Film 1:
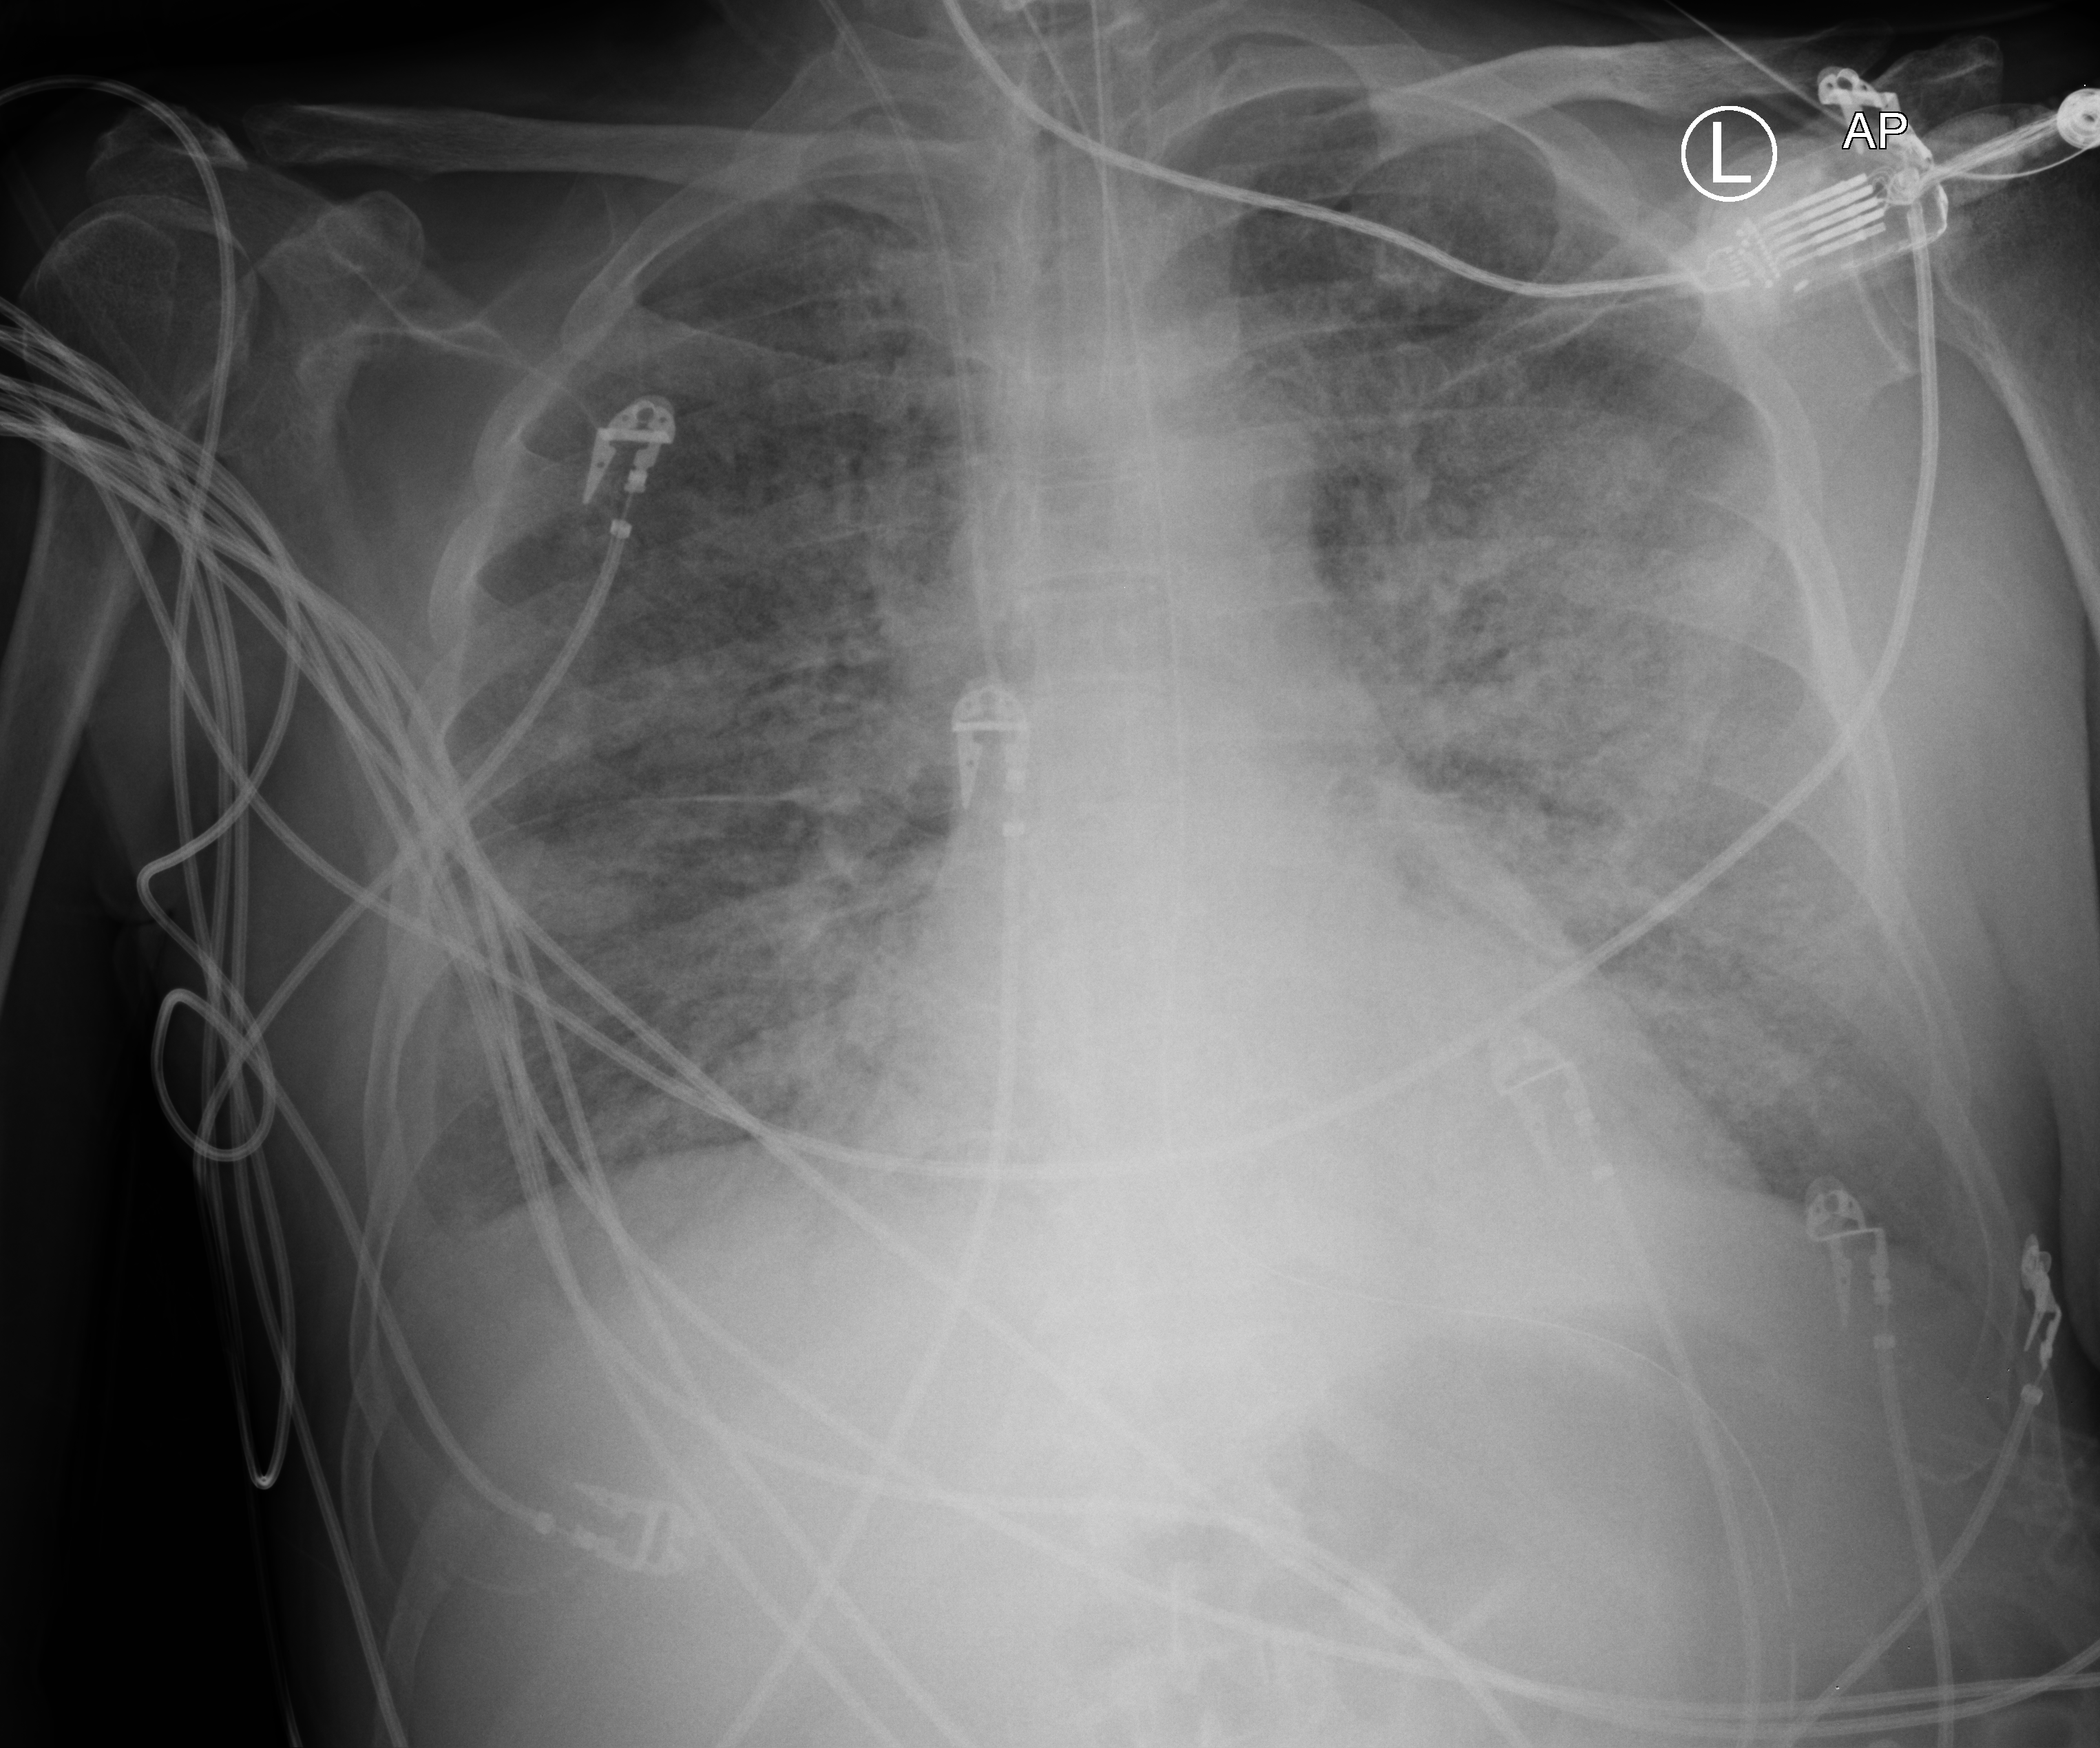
Chest X-ray, frontal view.
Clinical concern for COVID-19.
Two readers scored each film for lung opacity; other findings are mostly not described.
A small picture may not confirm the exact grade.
Right lung: mixed opacity, mostly ground-glass, involving over 75%. Left lung: mixed opacity, mostly consolidation, involving over 75%.
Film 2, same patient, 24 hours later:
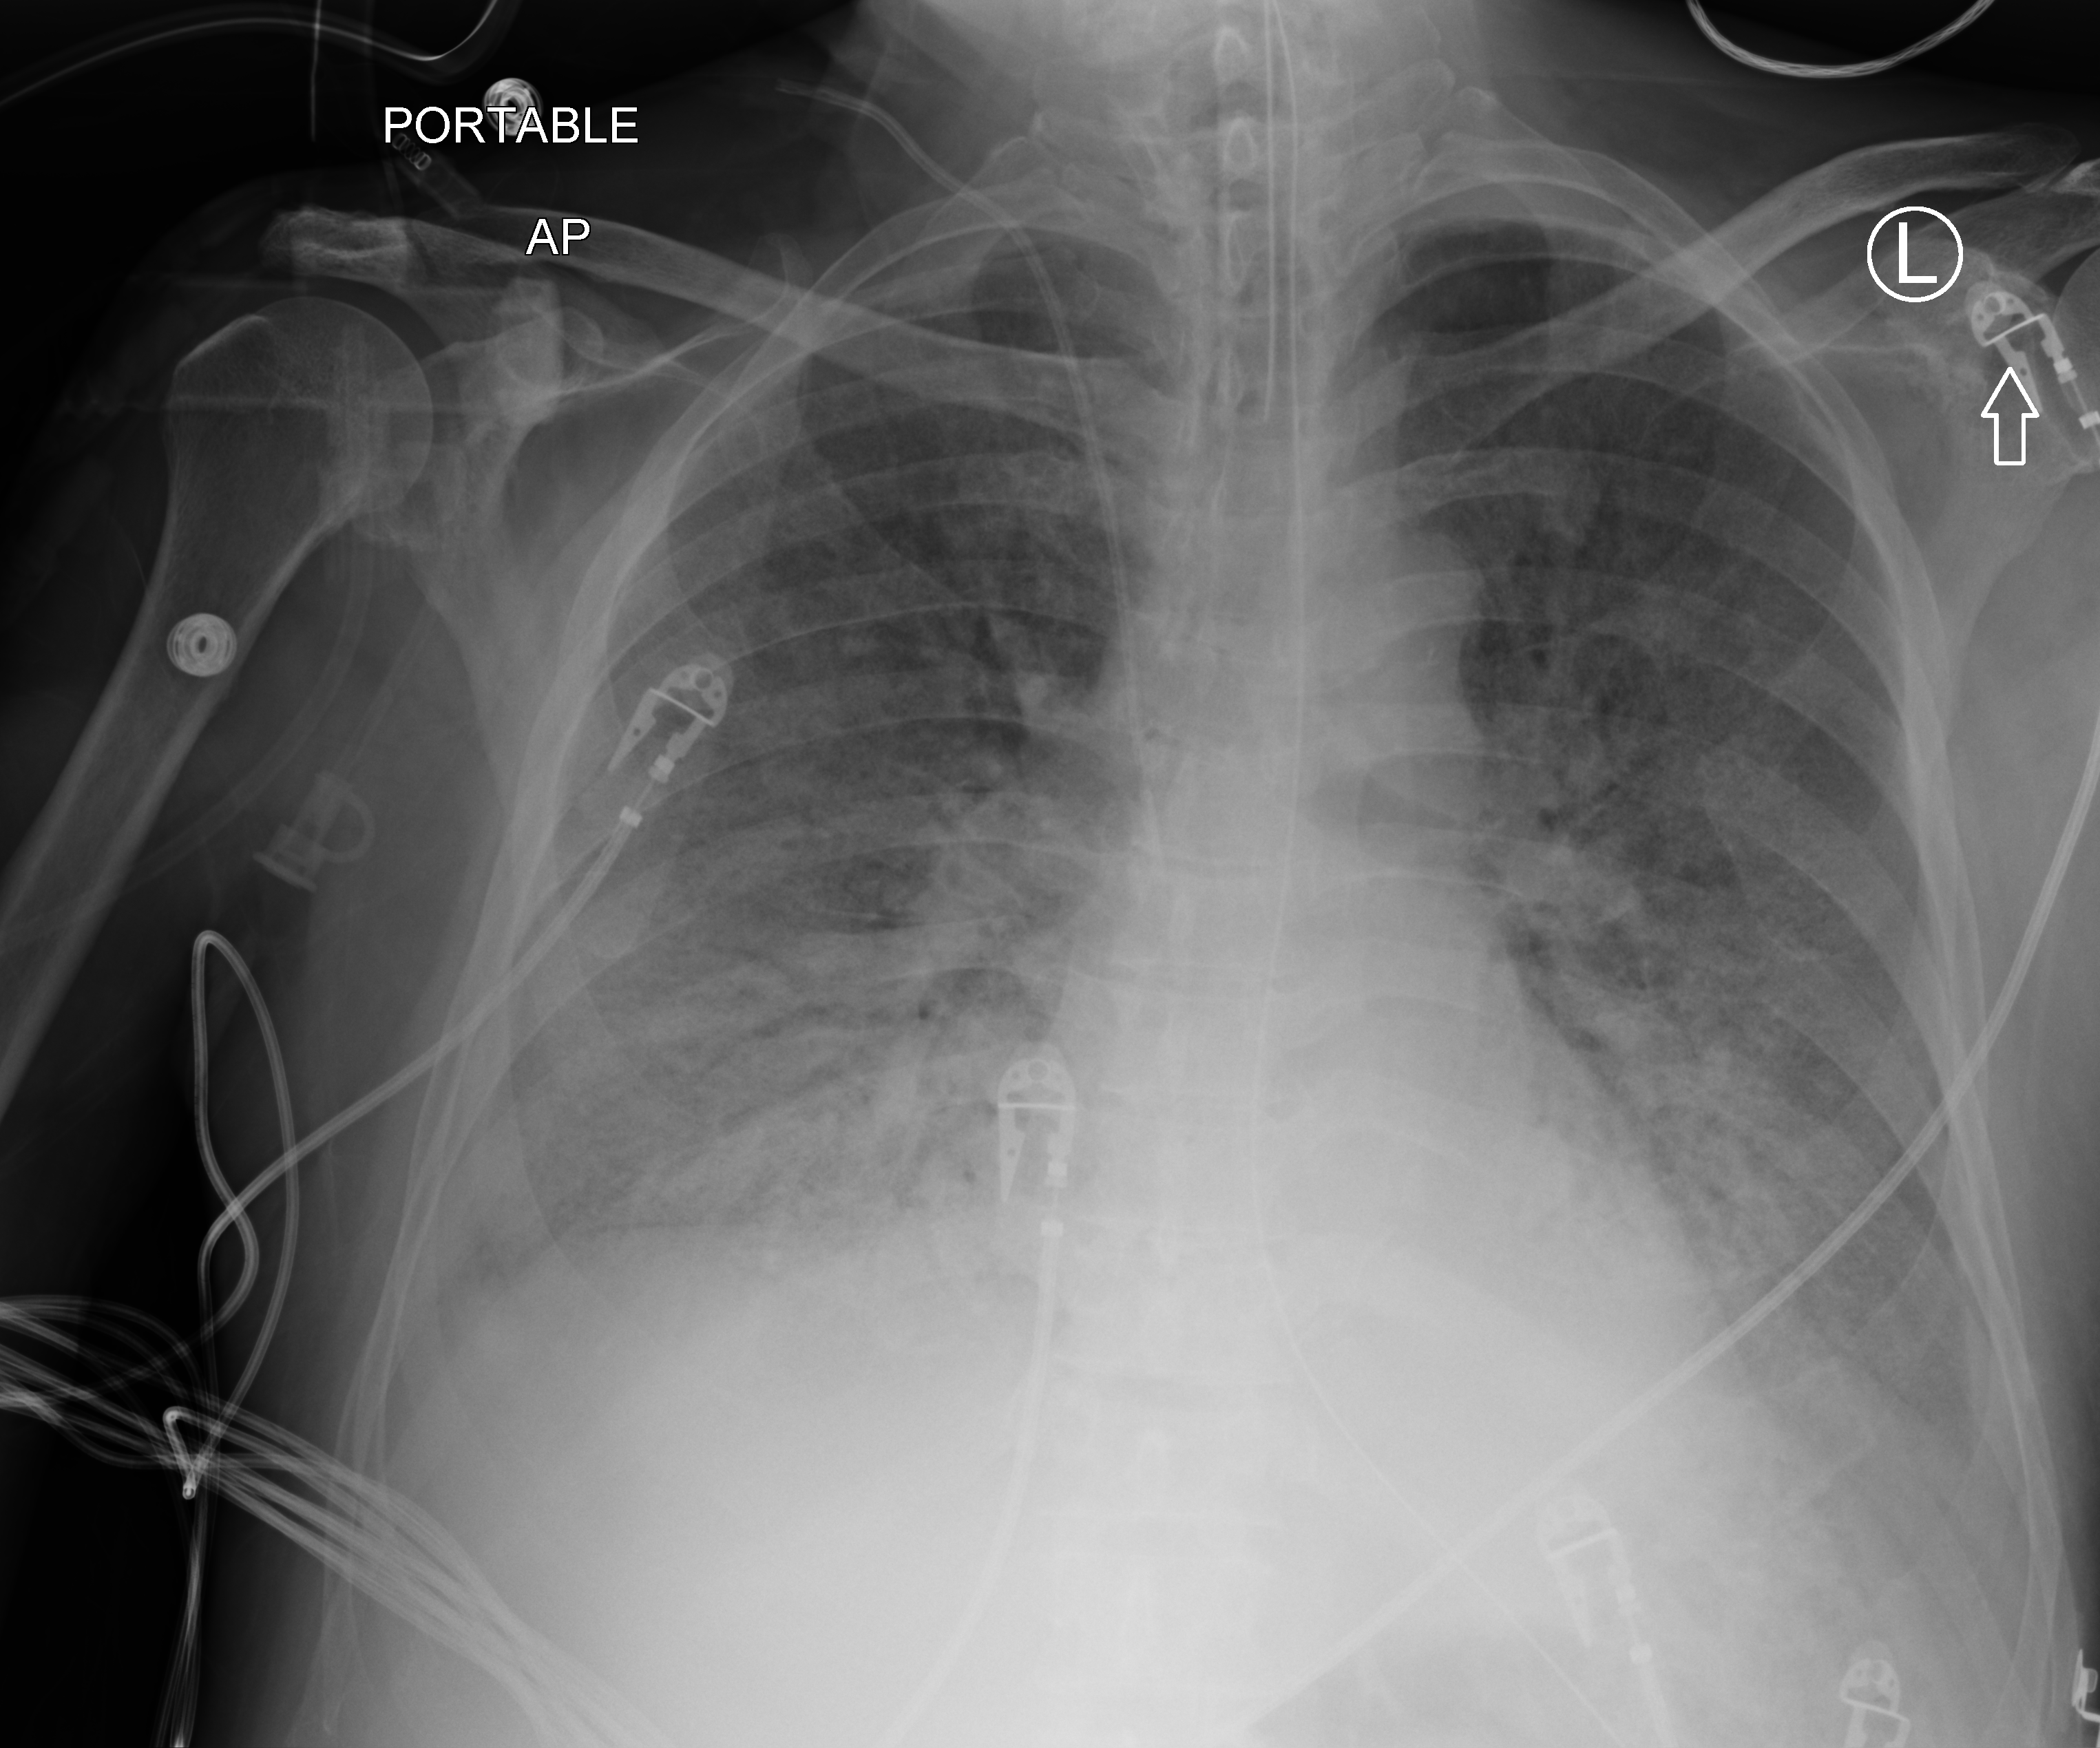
Right lung: one reader saw mixed opacity, mostly consolidation, involving 51–75%; the other saw mixed opacity, mostly ground-glass, involving over 75%. Left lung: one reader saw mixed opacity, mostly consolidation, involving 51–75%; the other saw mixed opacity, mostly ground-glass, involving over 75%.
From the first film to the last, mean total extent fell from 8 to 7 of 8.